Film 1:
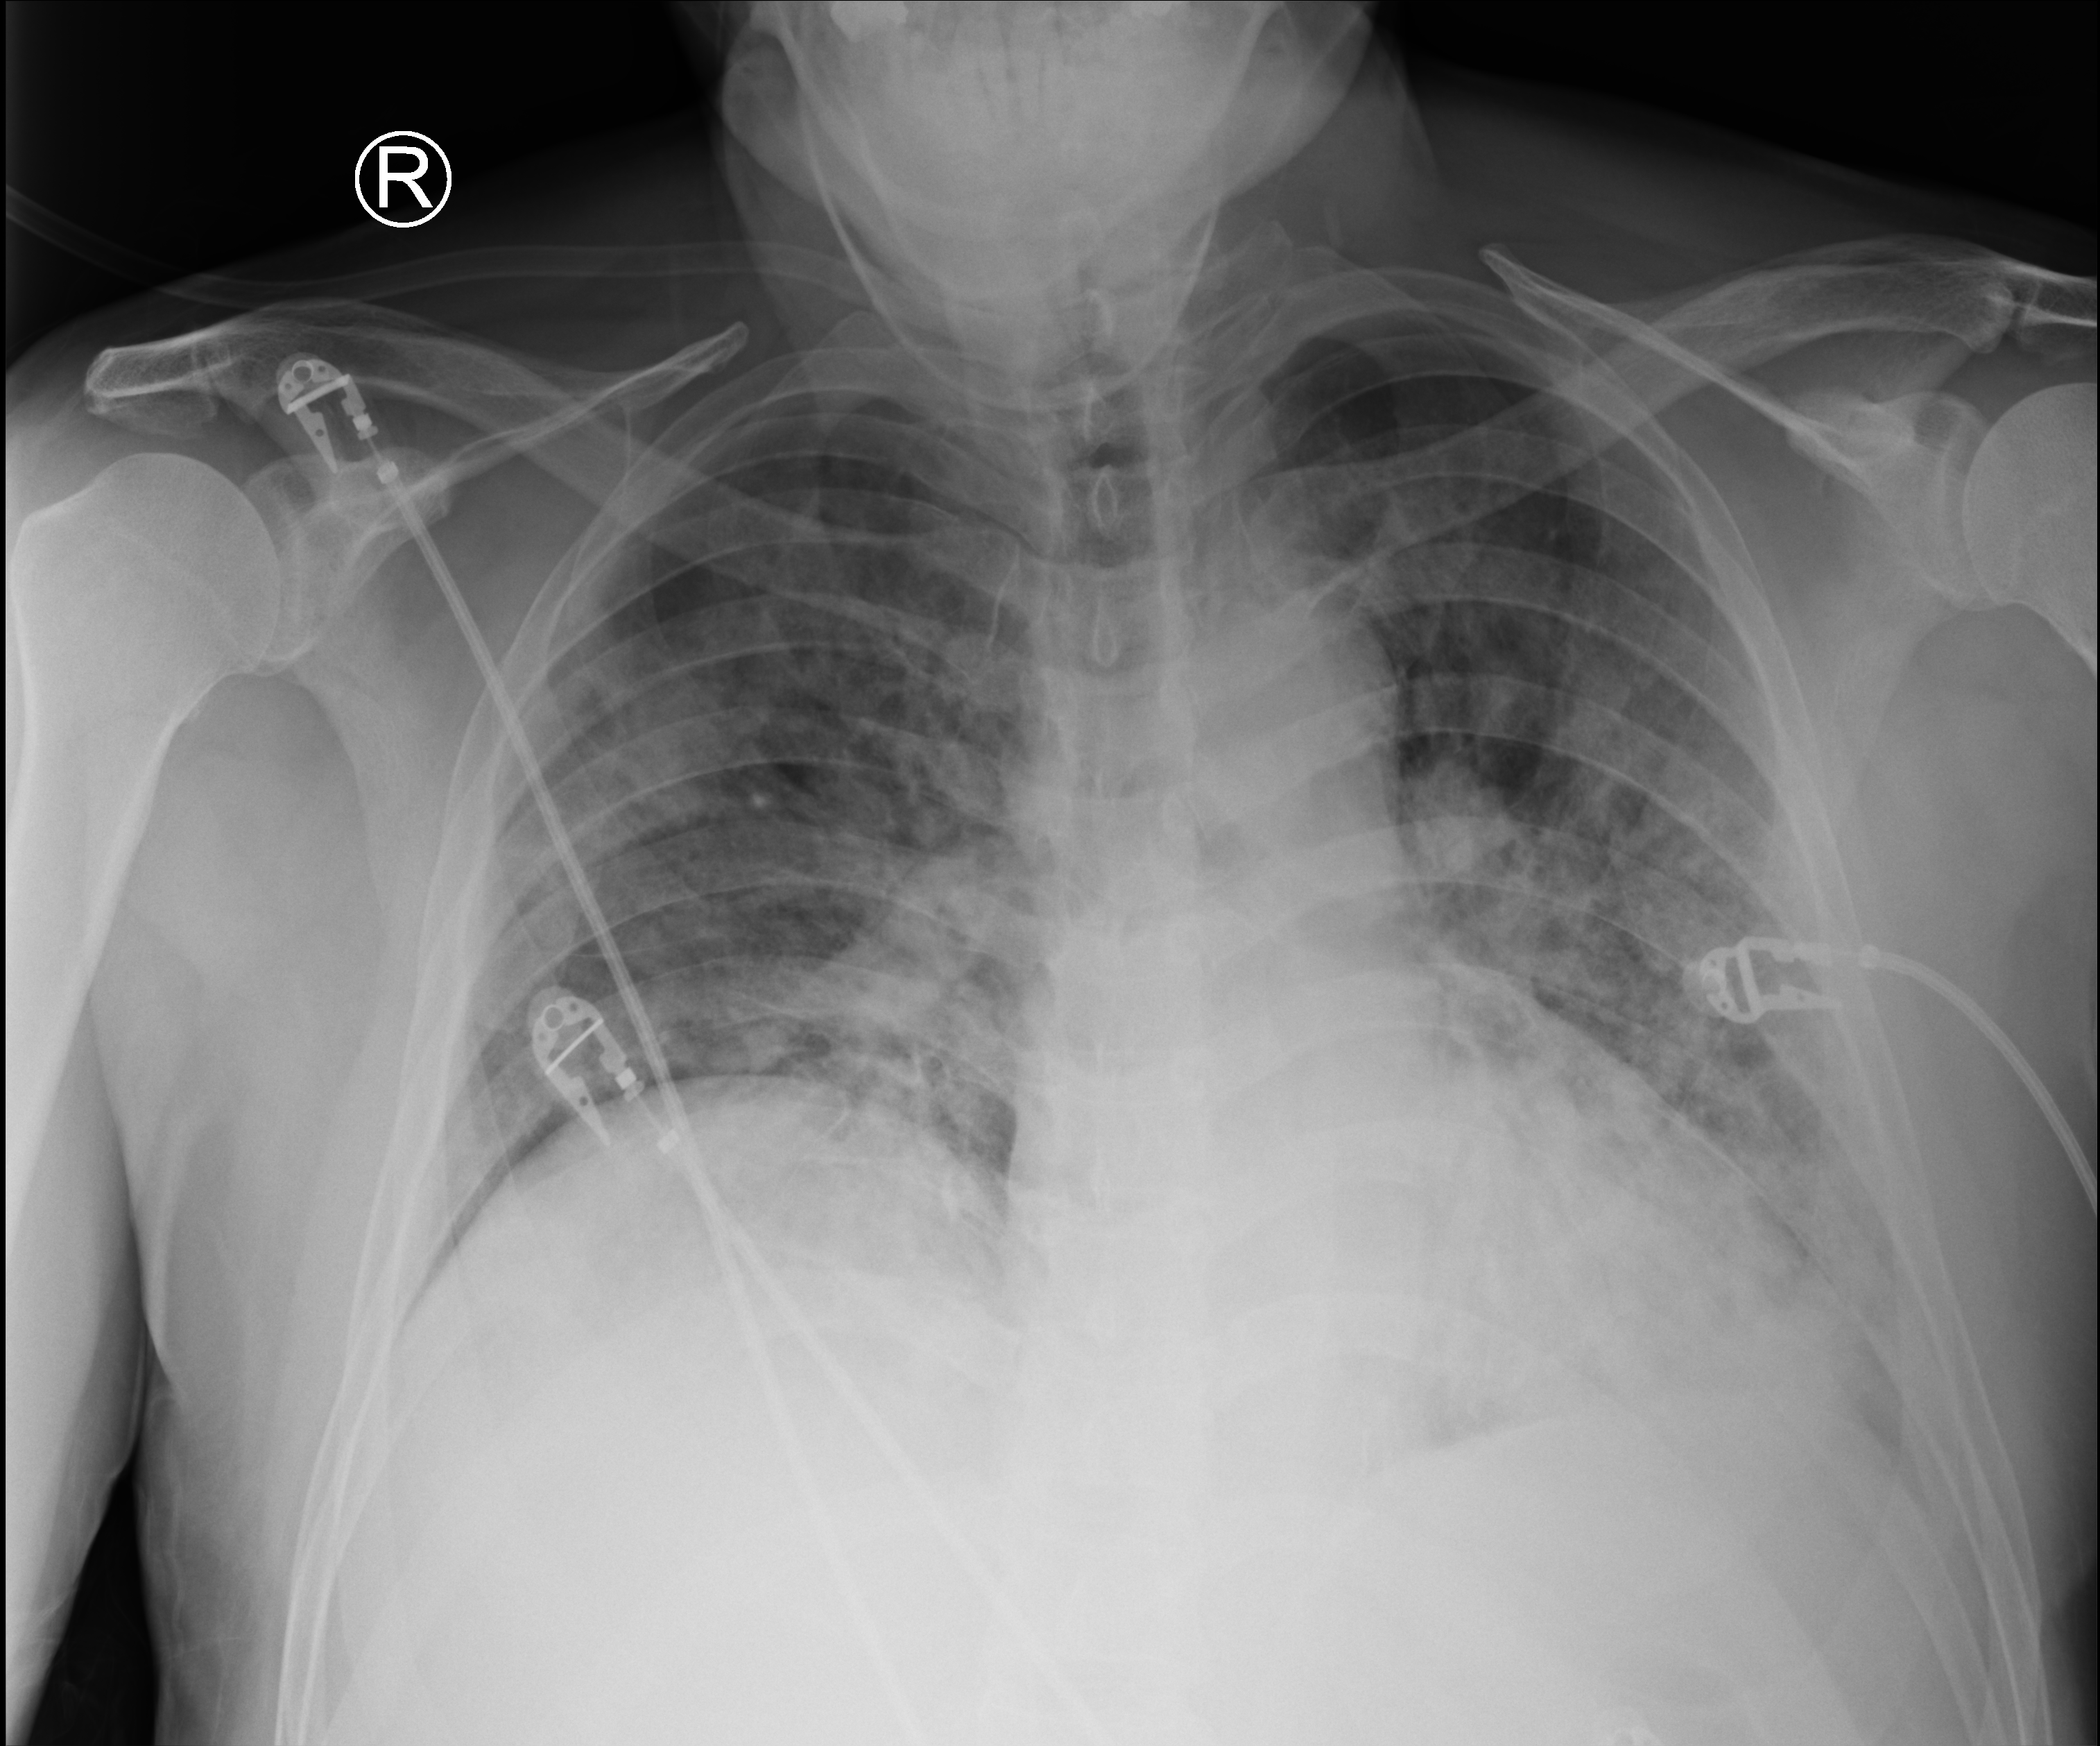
Chest X-ray, frontal view.
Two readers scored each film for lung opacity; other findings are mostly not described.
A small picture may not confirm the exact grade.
Right lung: mixed opacity, mostly ground-glass, involving 51–100% (readers differ). Left lung: mixed opacity, mostly consolidation, involving 51–100% (readers differ).
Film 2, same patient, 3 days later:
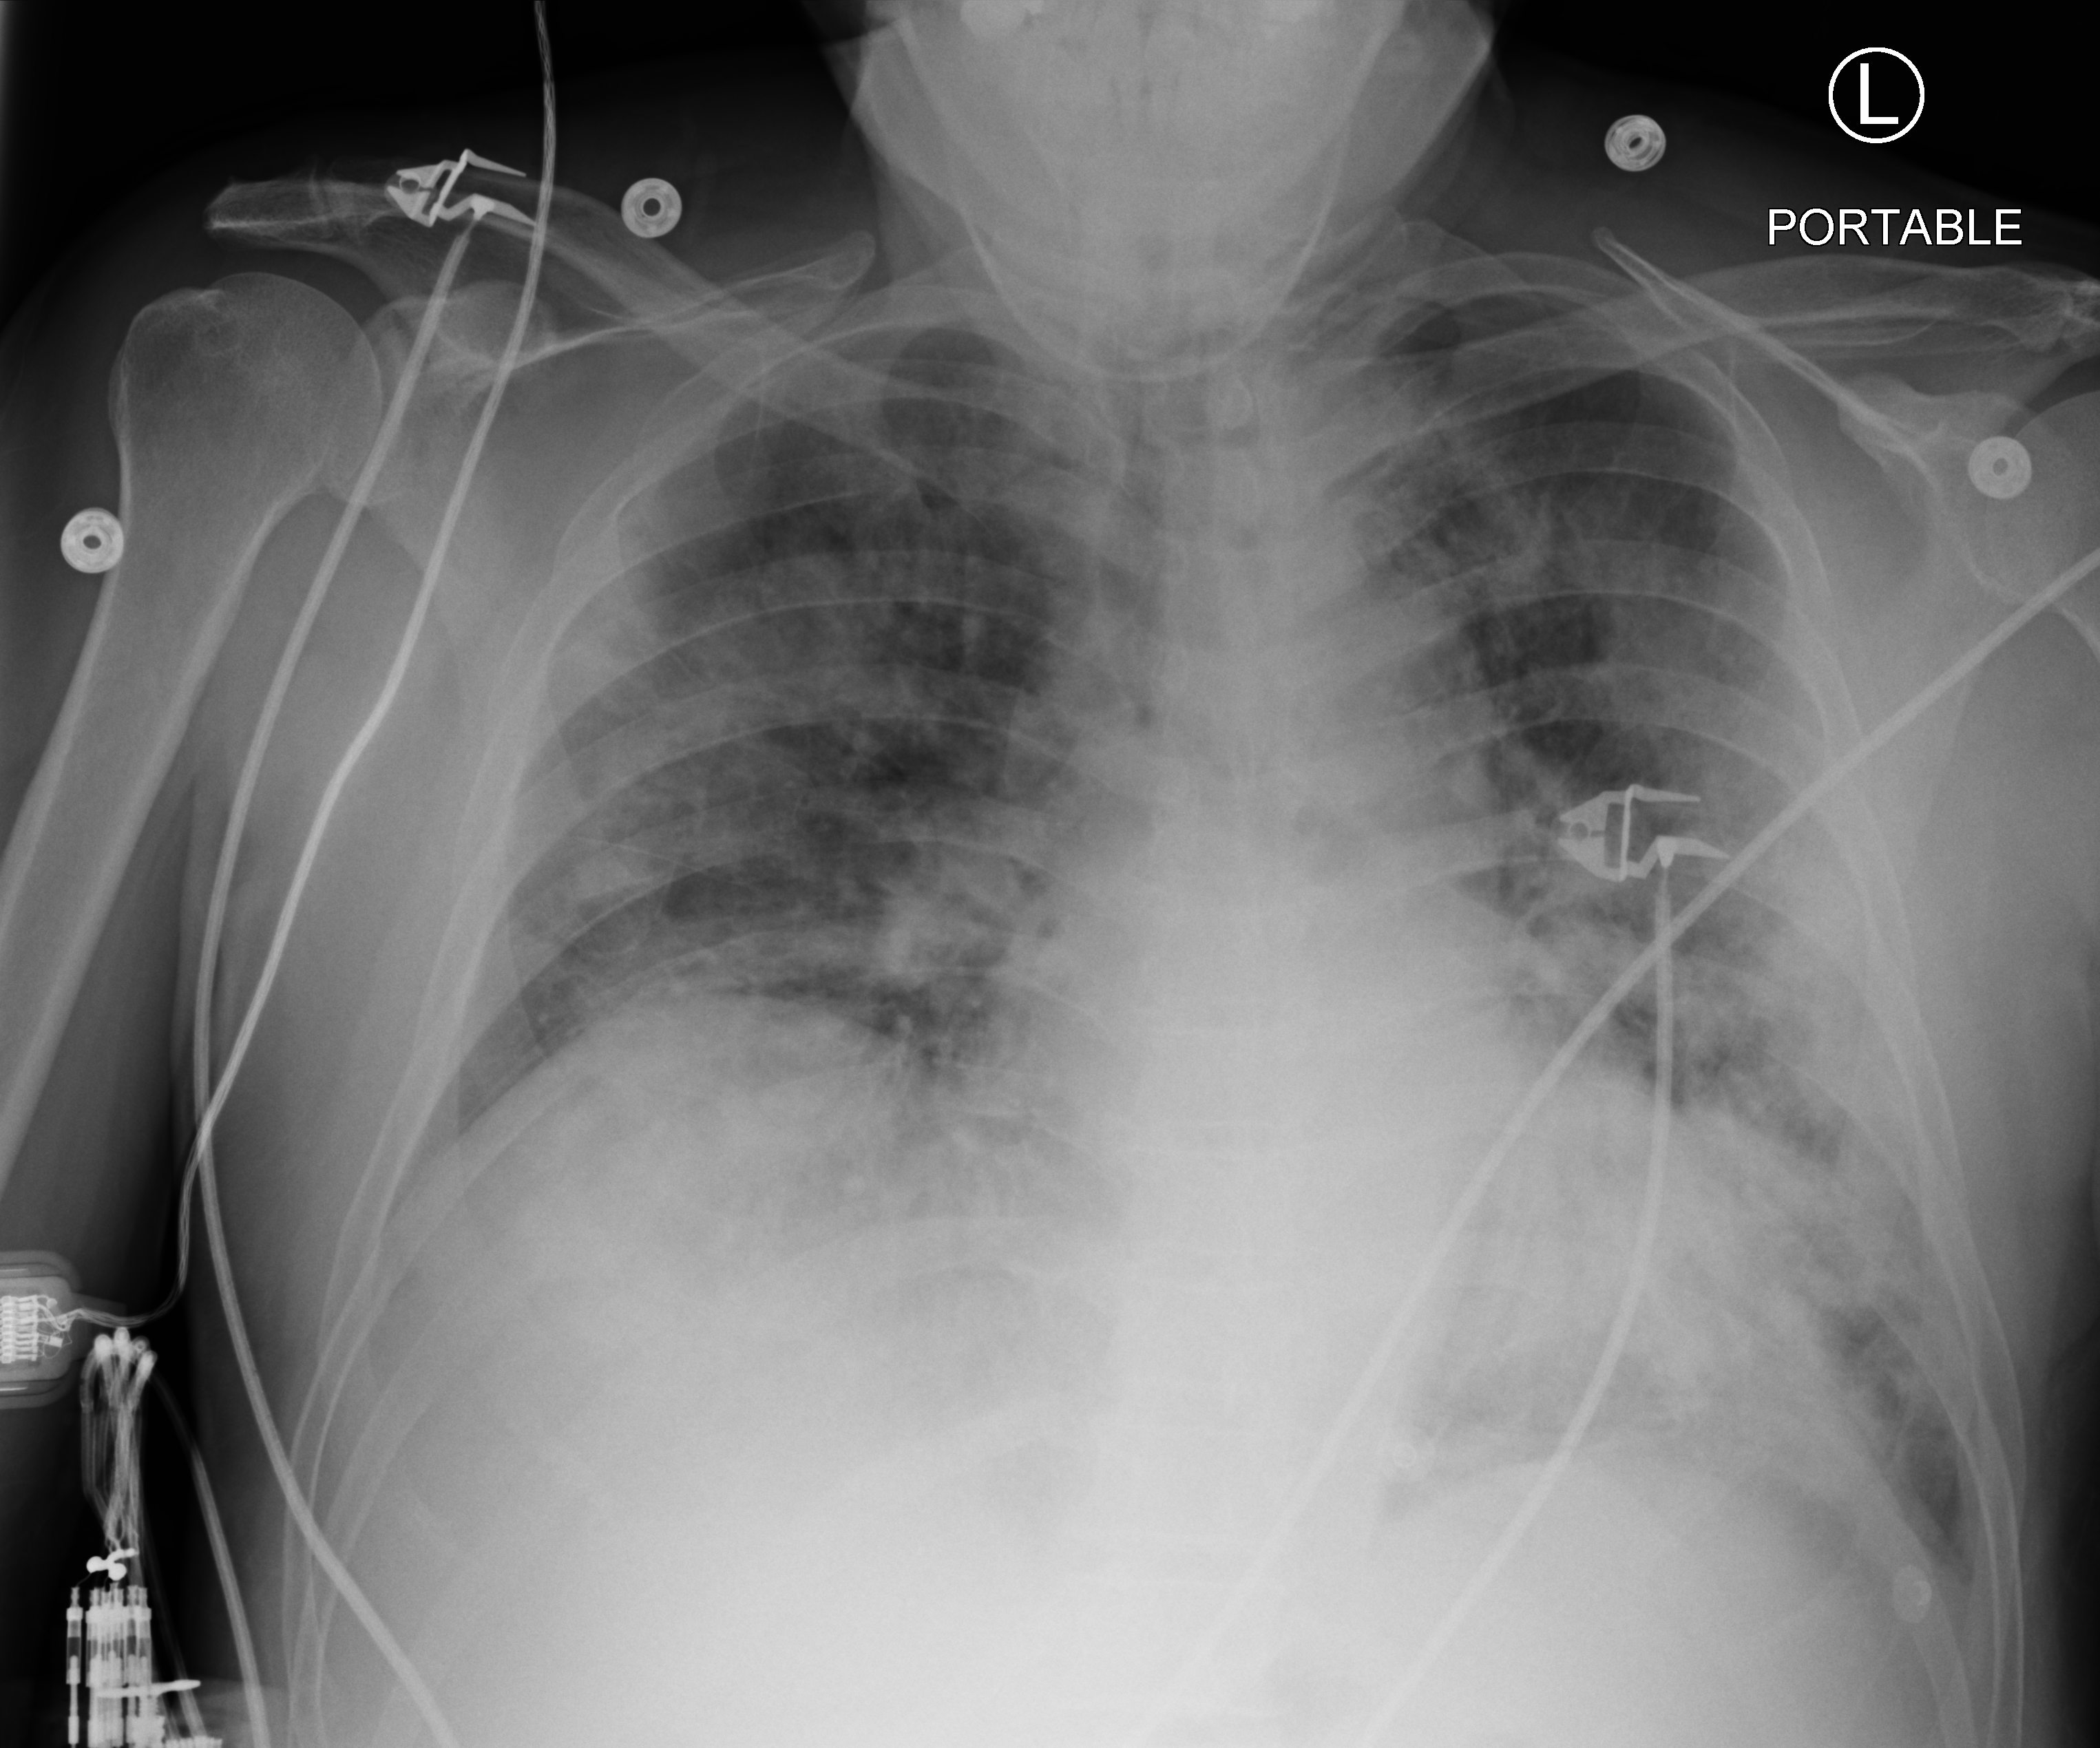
Right lung: one reader saw mixed opacity, mostly consolidation, involving over 75%; the other saw mixed opacity, mostly ground-glass, involving 51–75%. Left lung: mixed opacity, mostly consolidation, involving 51–100% (readers differ).
Mean total extent is 7 of 8 on both the first and the last film.